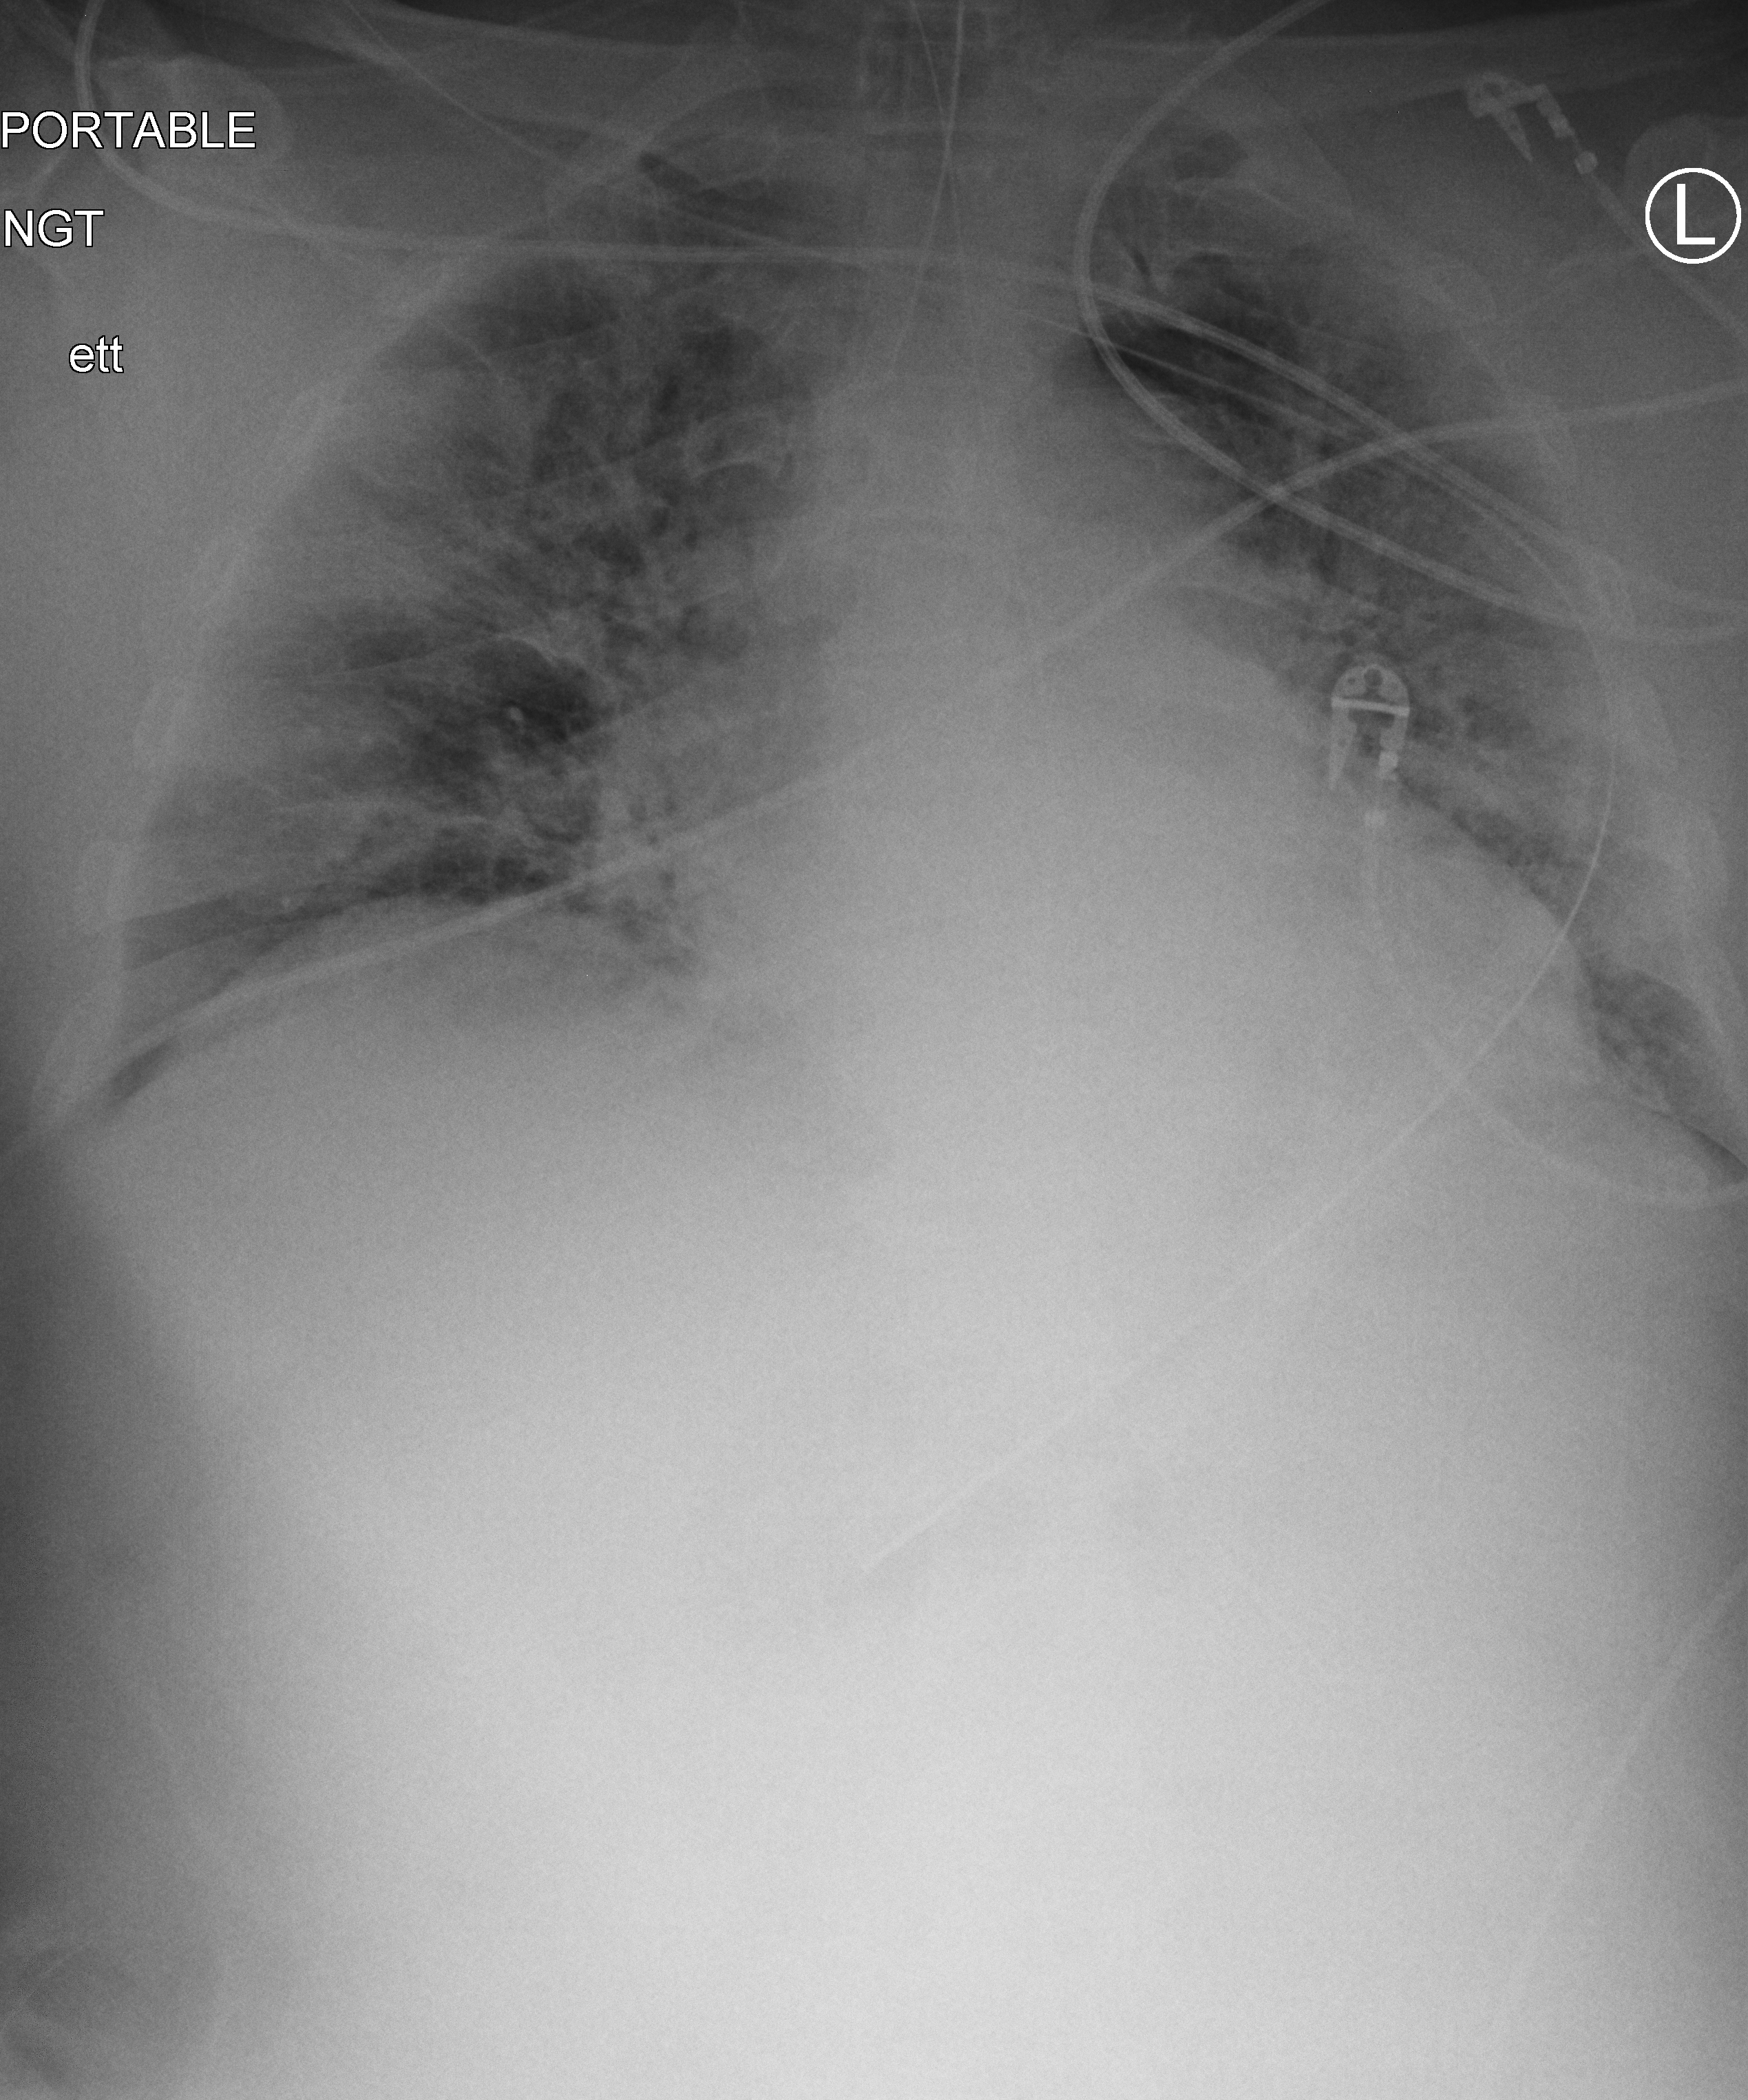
Chest X-ray, frontal view.
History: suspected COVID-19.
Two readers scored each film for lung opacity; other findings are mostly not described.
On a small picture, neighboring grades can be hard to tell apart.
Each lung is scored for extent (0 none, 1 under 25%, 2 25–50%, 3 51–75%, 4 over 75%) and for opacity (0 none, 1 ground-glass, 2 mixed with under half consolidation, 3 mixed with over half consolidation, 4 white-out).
{"reads": [{"right_extent": 3, "right_opacity": 2, "left_extent": 3, "left_opacity": 1}, {"right_extent": 3, "right_opacity": 2, "left_extent": 4, "left_opacity": 2}]}